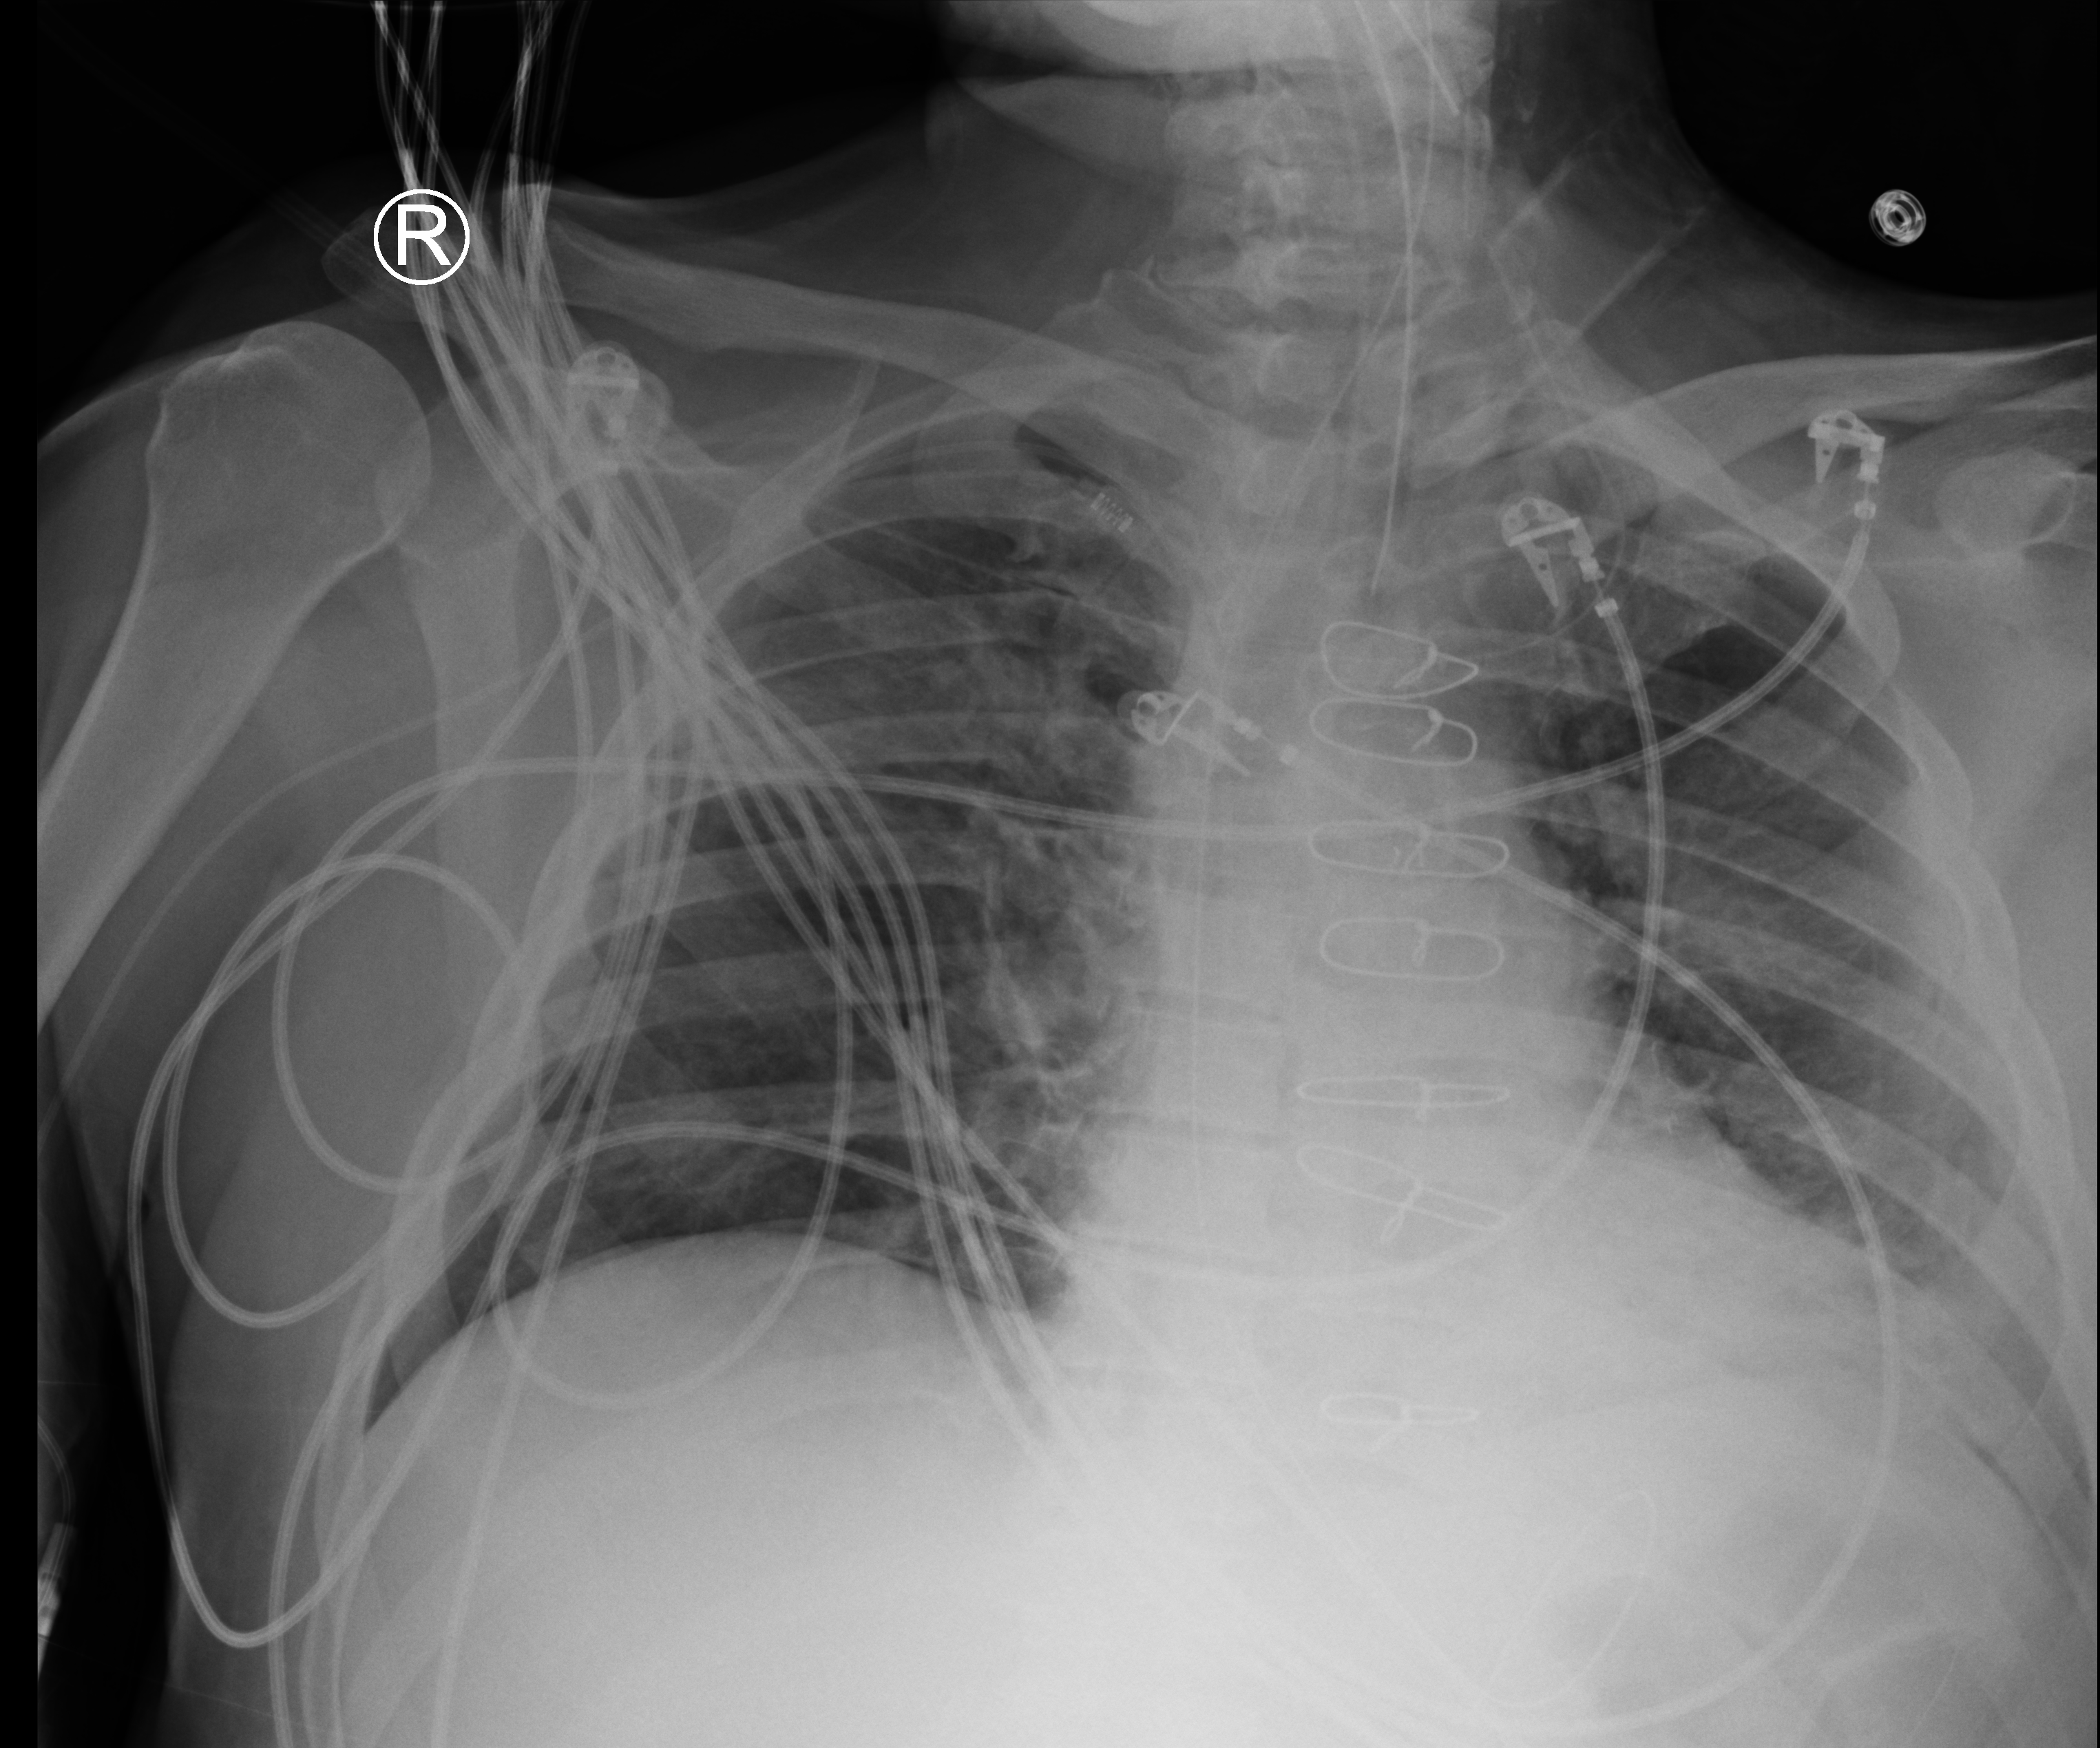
Frontal chest radiograph.
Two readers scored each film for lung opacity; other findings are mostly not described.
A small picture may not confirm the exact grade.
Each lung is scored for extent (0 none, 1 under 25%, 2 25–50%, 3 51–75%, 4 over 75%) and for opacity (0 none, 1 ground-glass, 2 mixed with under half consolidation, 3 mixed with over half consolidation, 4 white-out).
{"reads": [{"right_extent": 2, "right_opacity": 1, "left_extent": 2, "left_opacity": 2}, {"right_extent": 3, "right_opacity": 1, "left_extent": 3, "left_opacity": 2}]}